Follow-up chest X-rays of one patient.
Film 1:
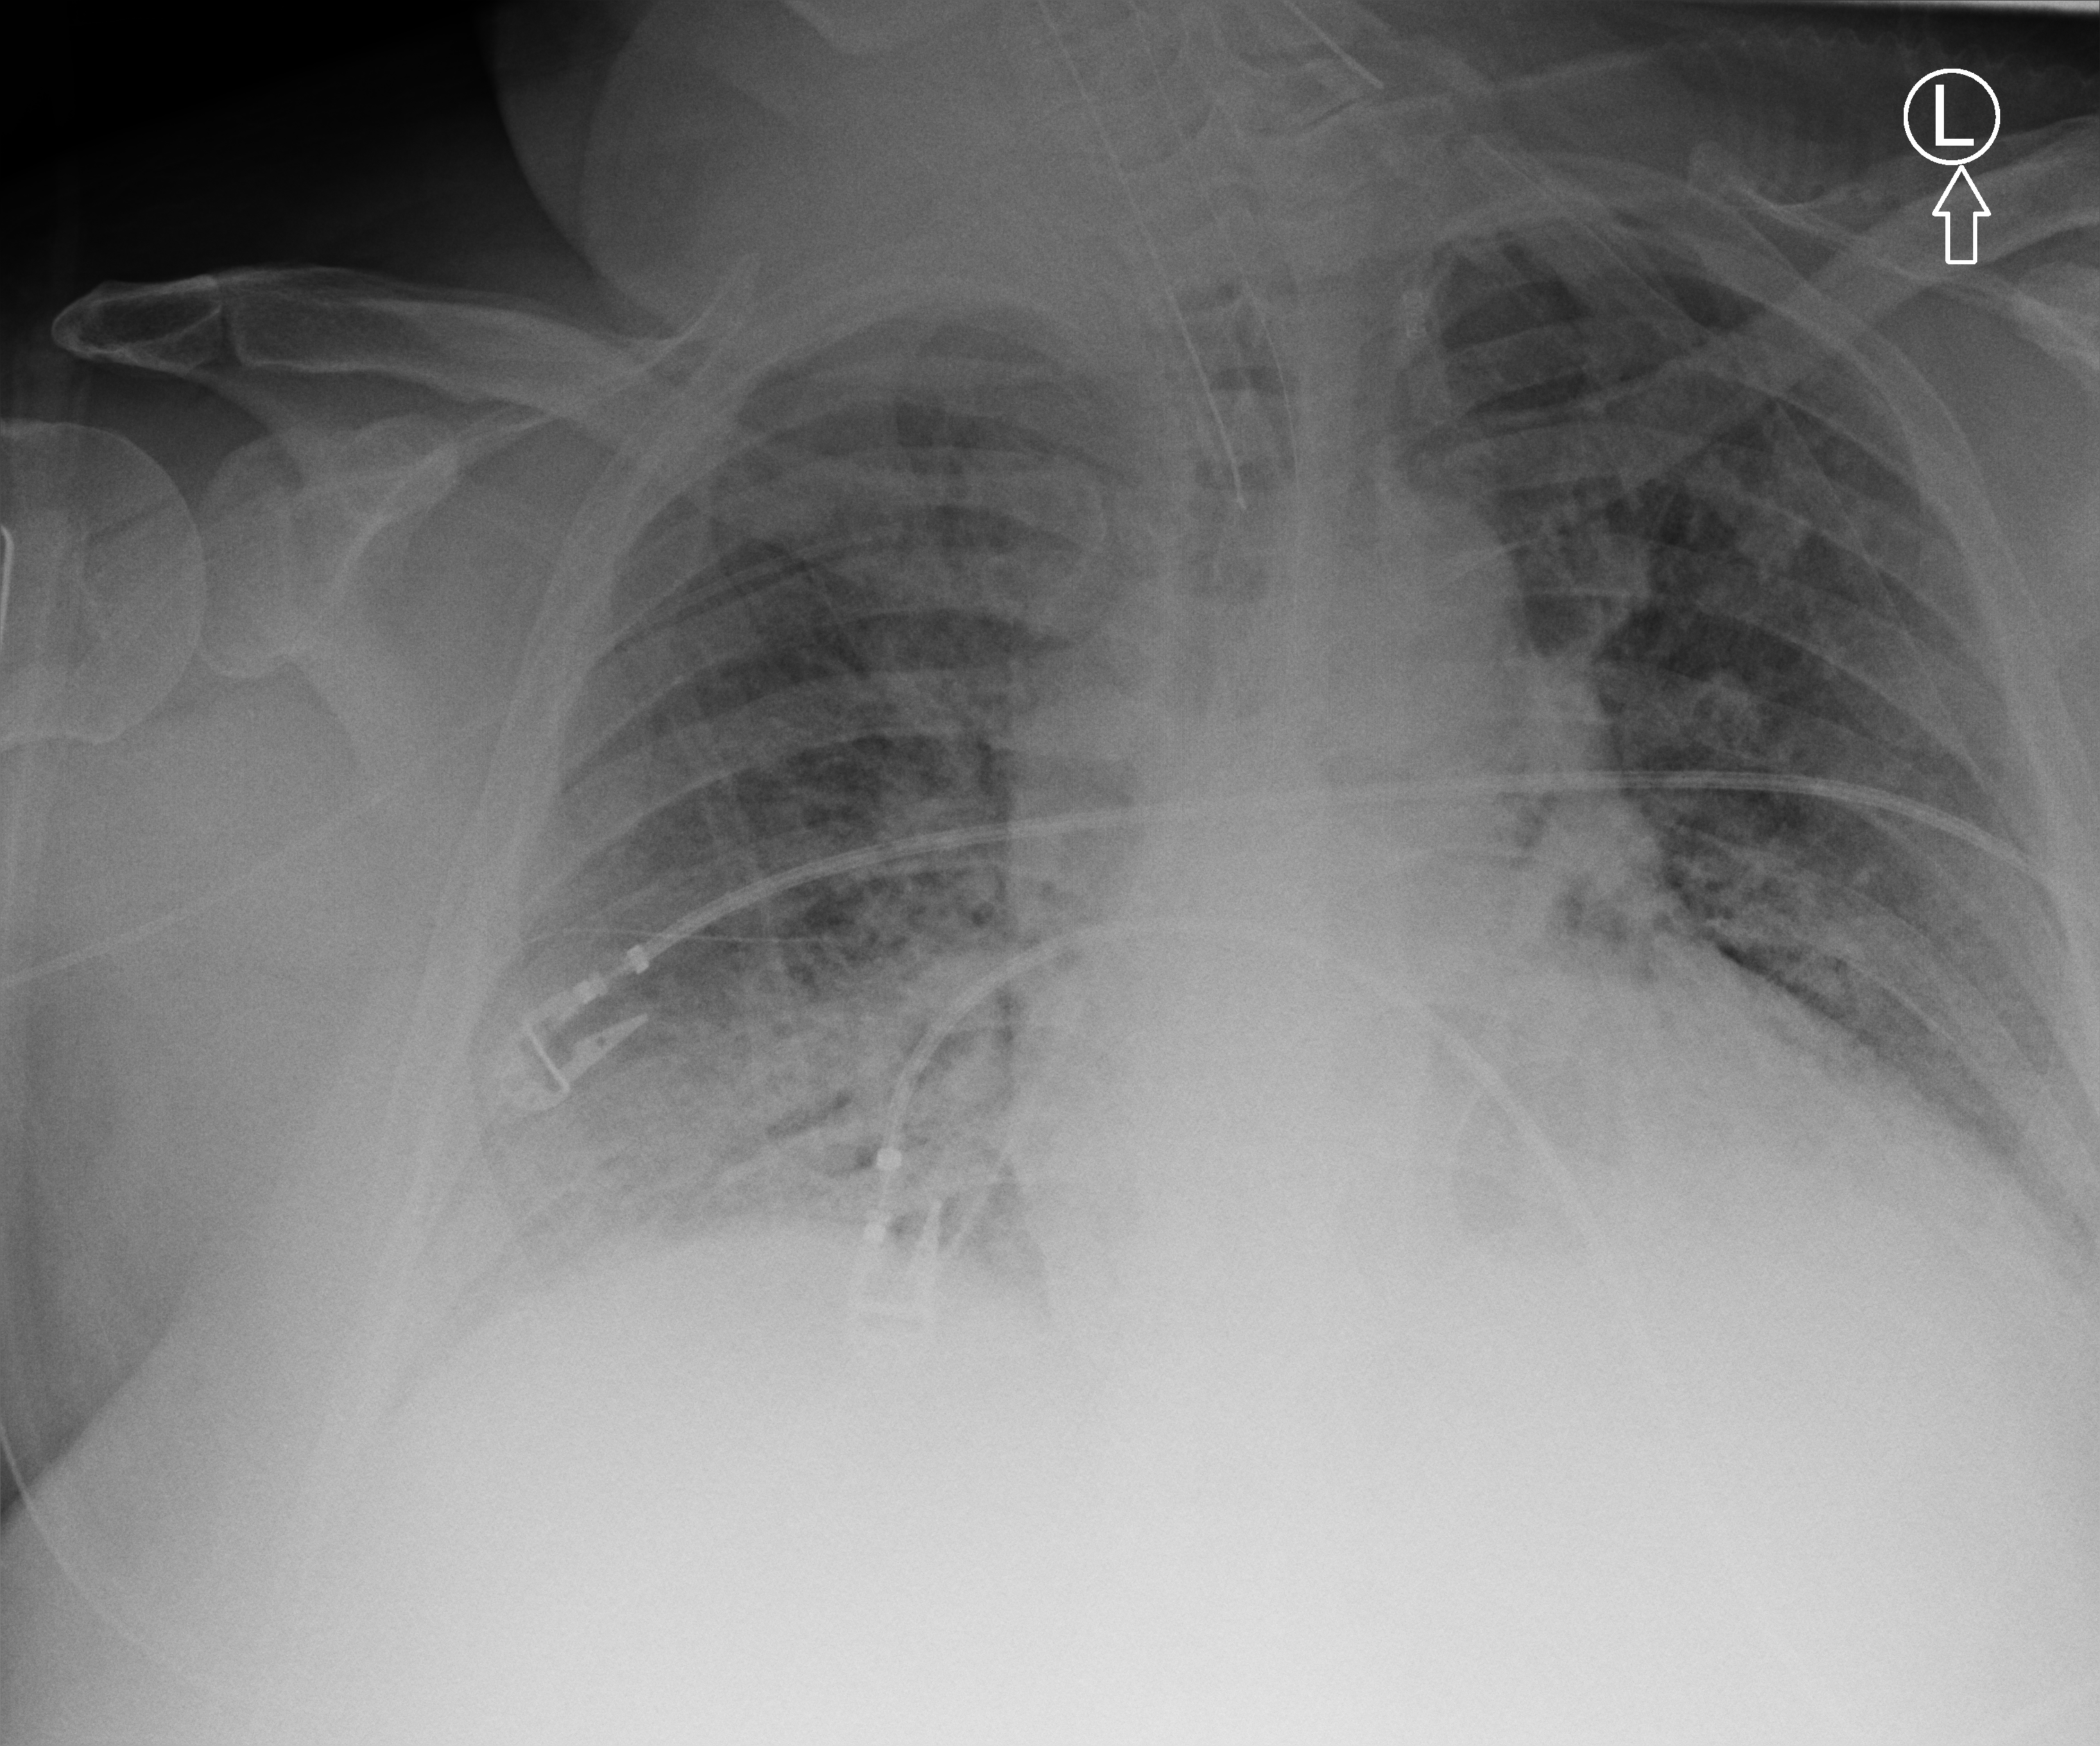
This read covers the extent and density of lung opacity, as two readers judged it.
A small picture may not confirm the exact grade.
Right lung: mixed opacity, mostly consolidation, involving over 75%. Left lung: mixed opacity, mostly ground-glass, involving 51–100% (readers differ).
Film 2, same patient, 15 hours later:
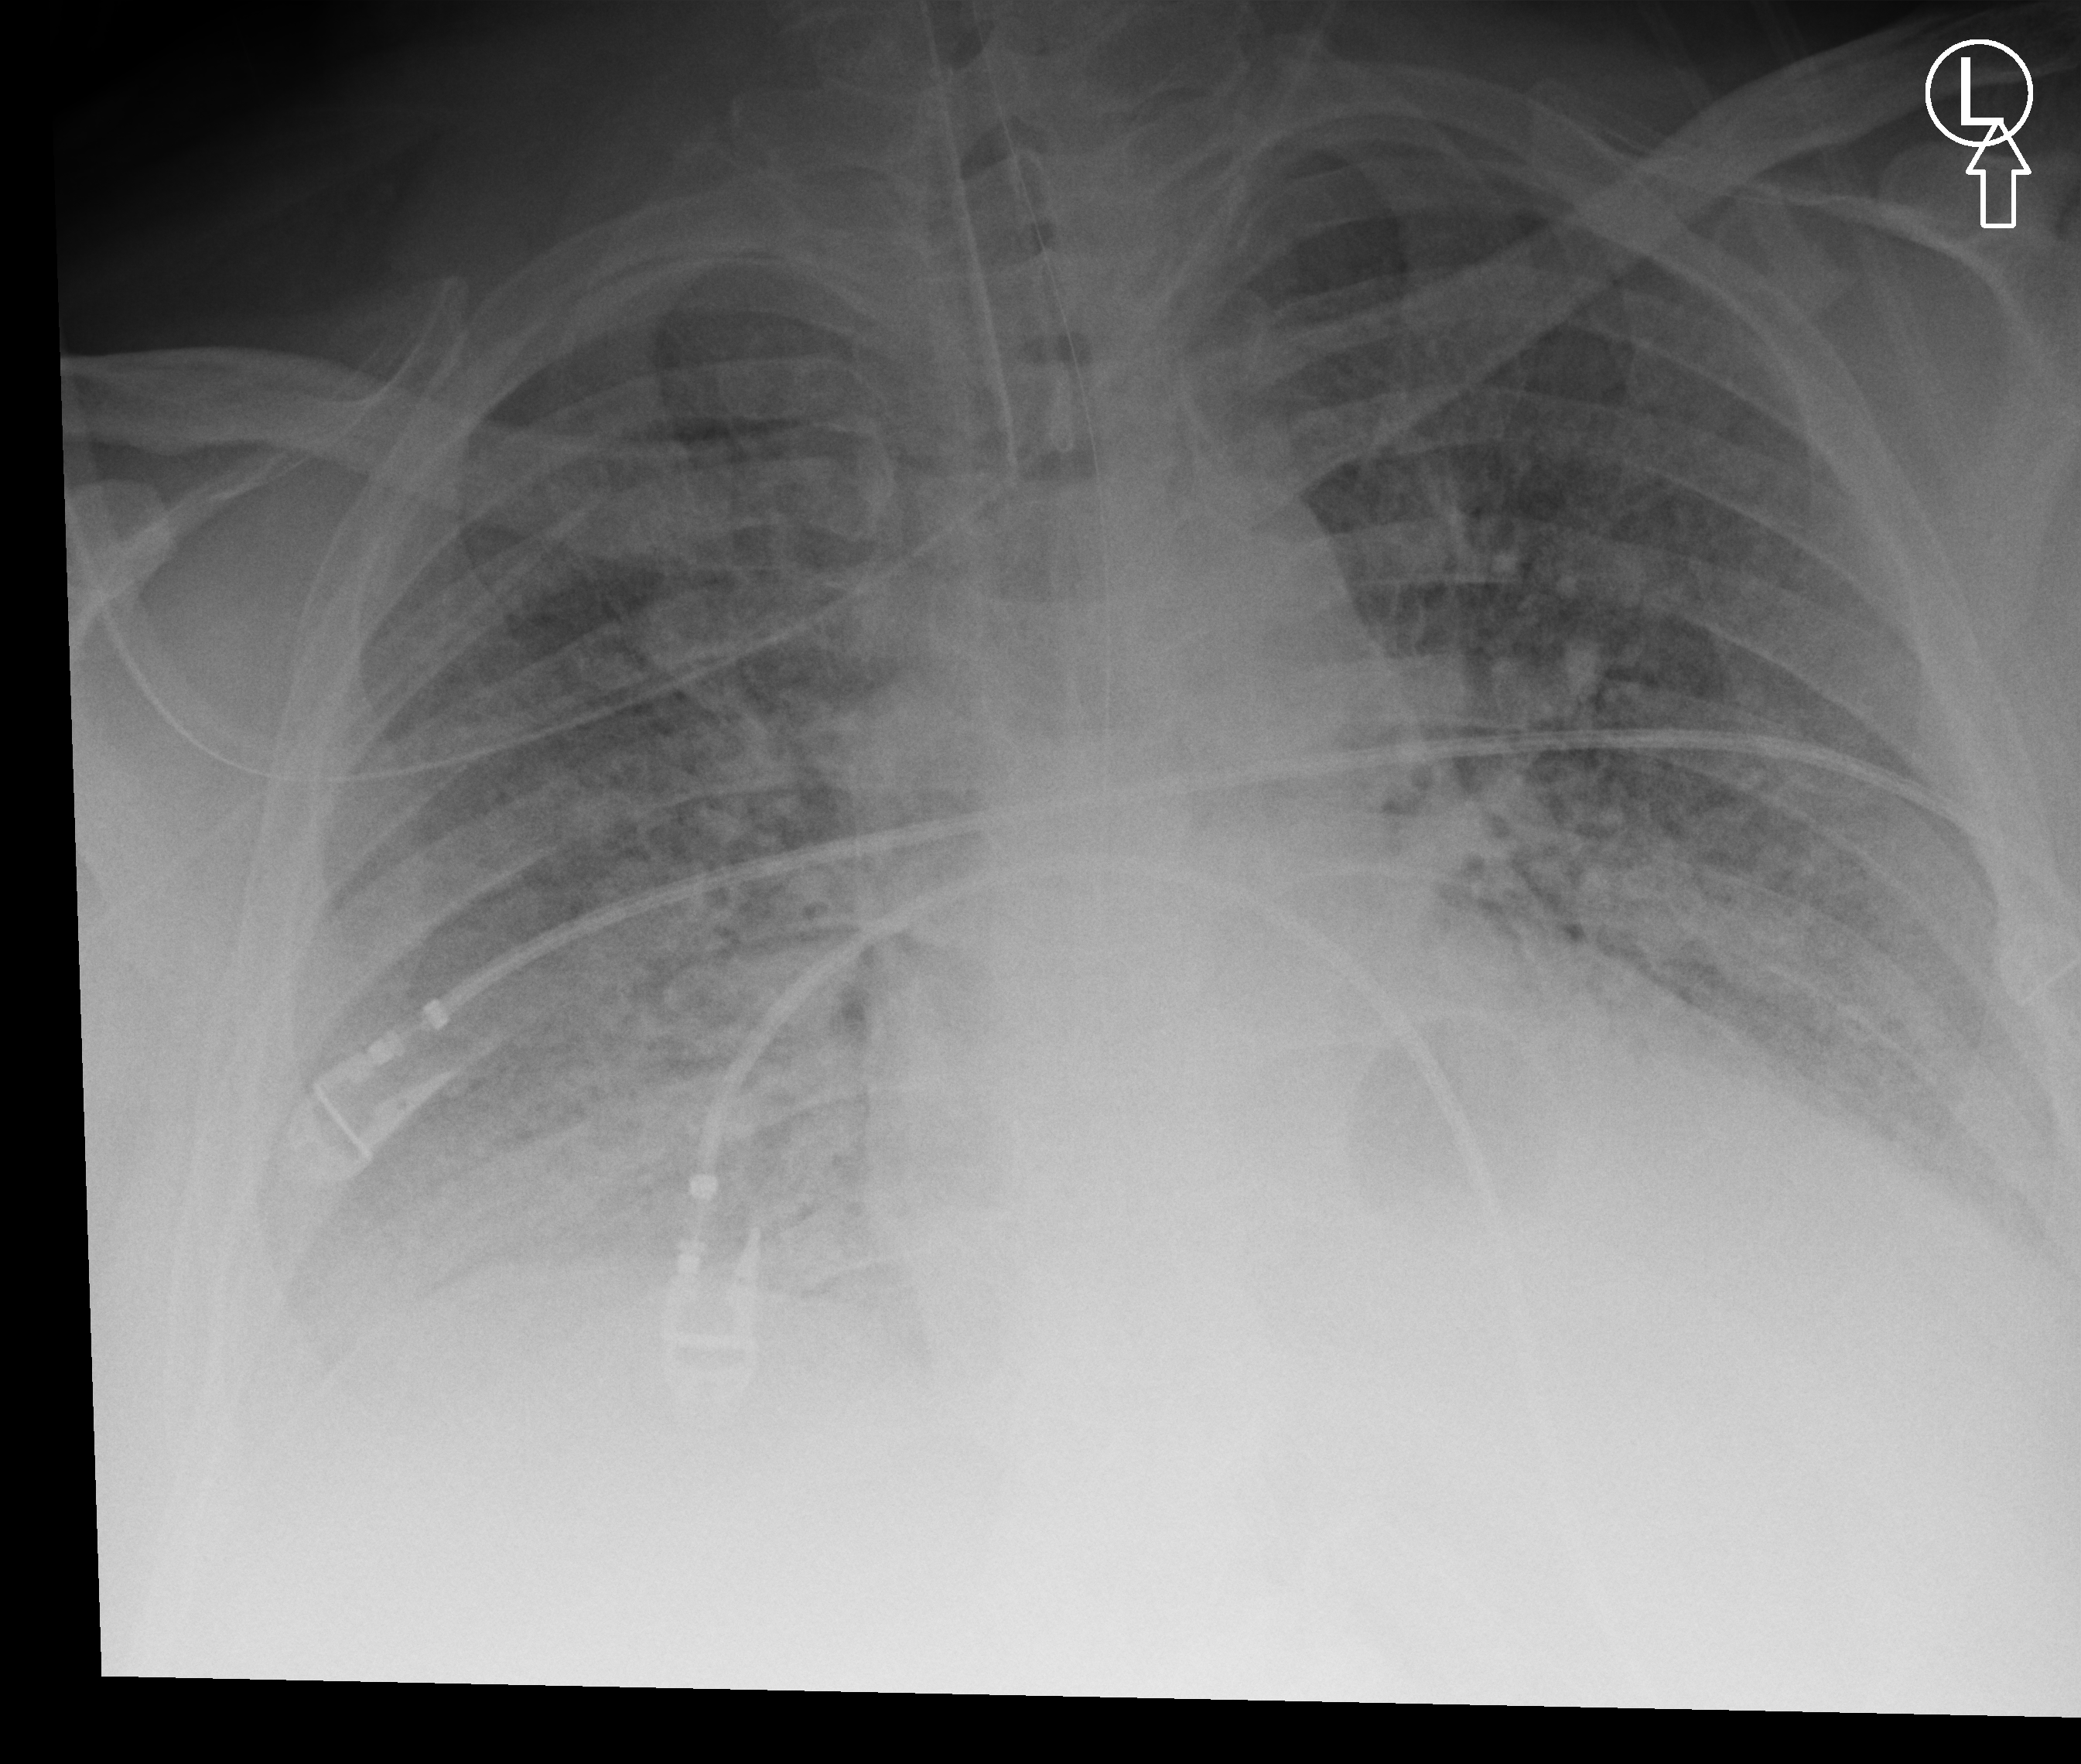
Right lung: one reader saw the densest grade of opacity (grade 4, white-out), involving over 75%; the other saw mixed opacity, mostly consolidation, involving over 75%. Left lung: mixed opacity, mostly consolidation, involving 51–100% (readers differ).
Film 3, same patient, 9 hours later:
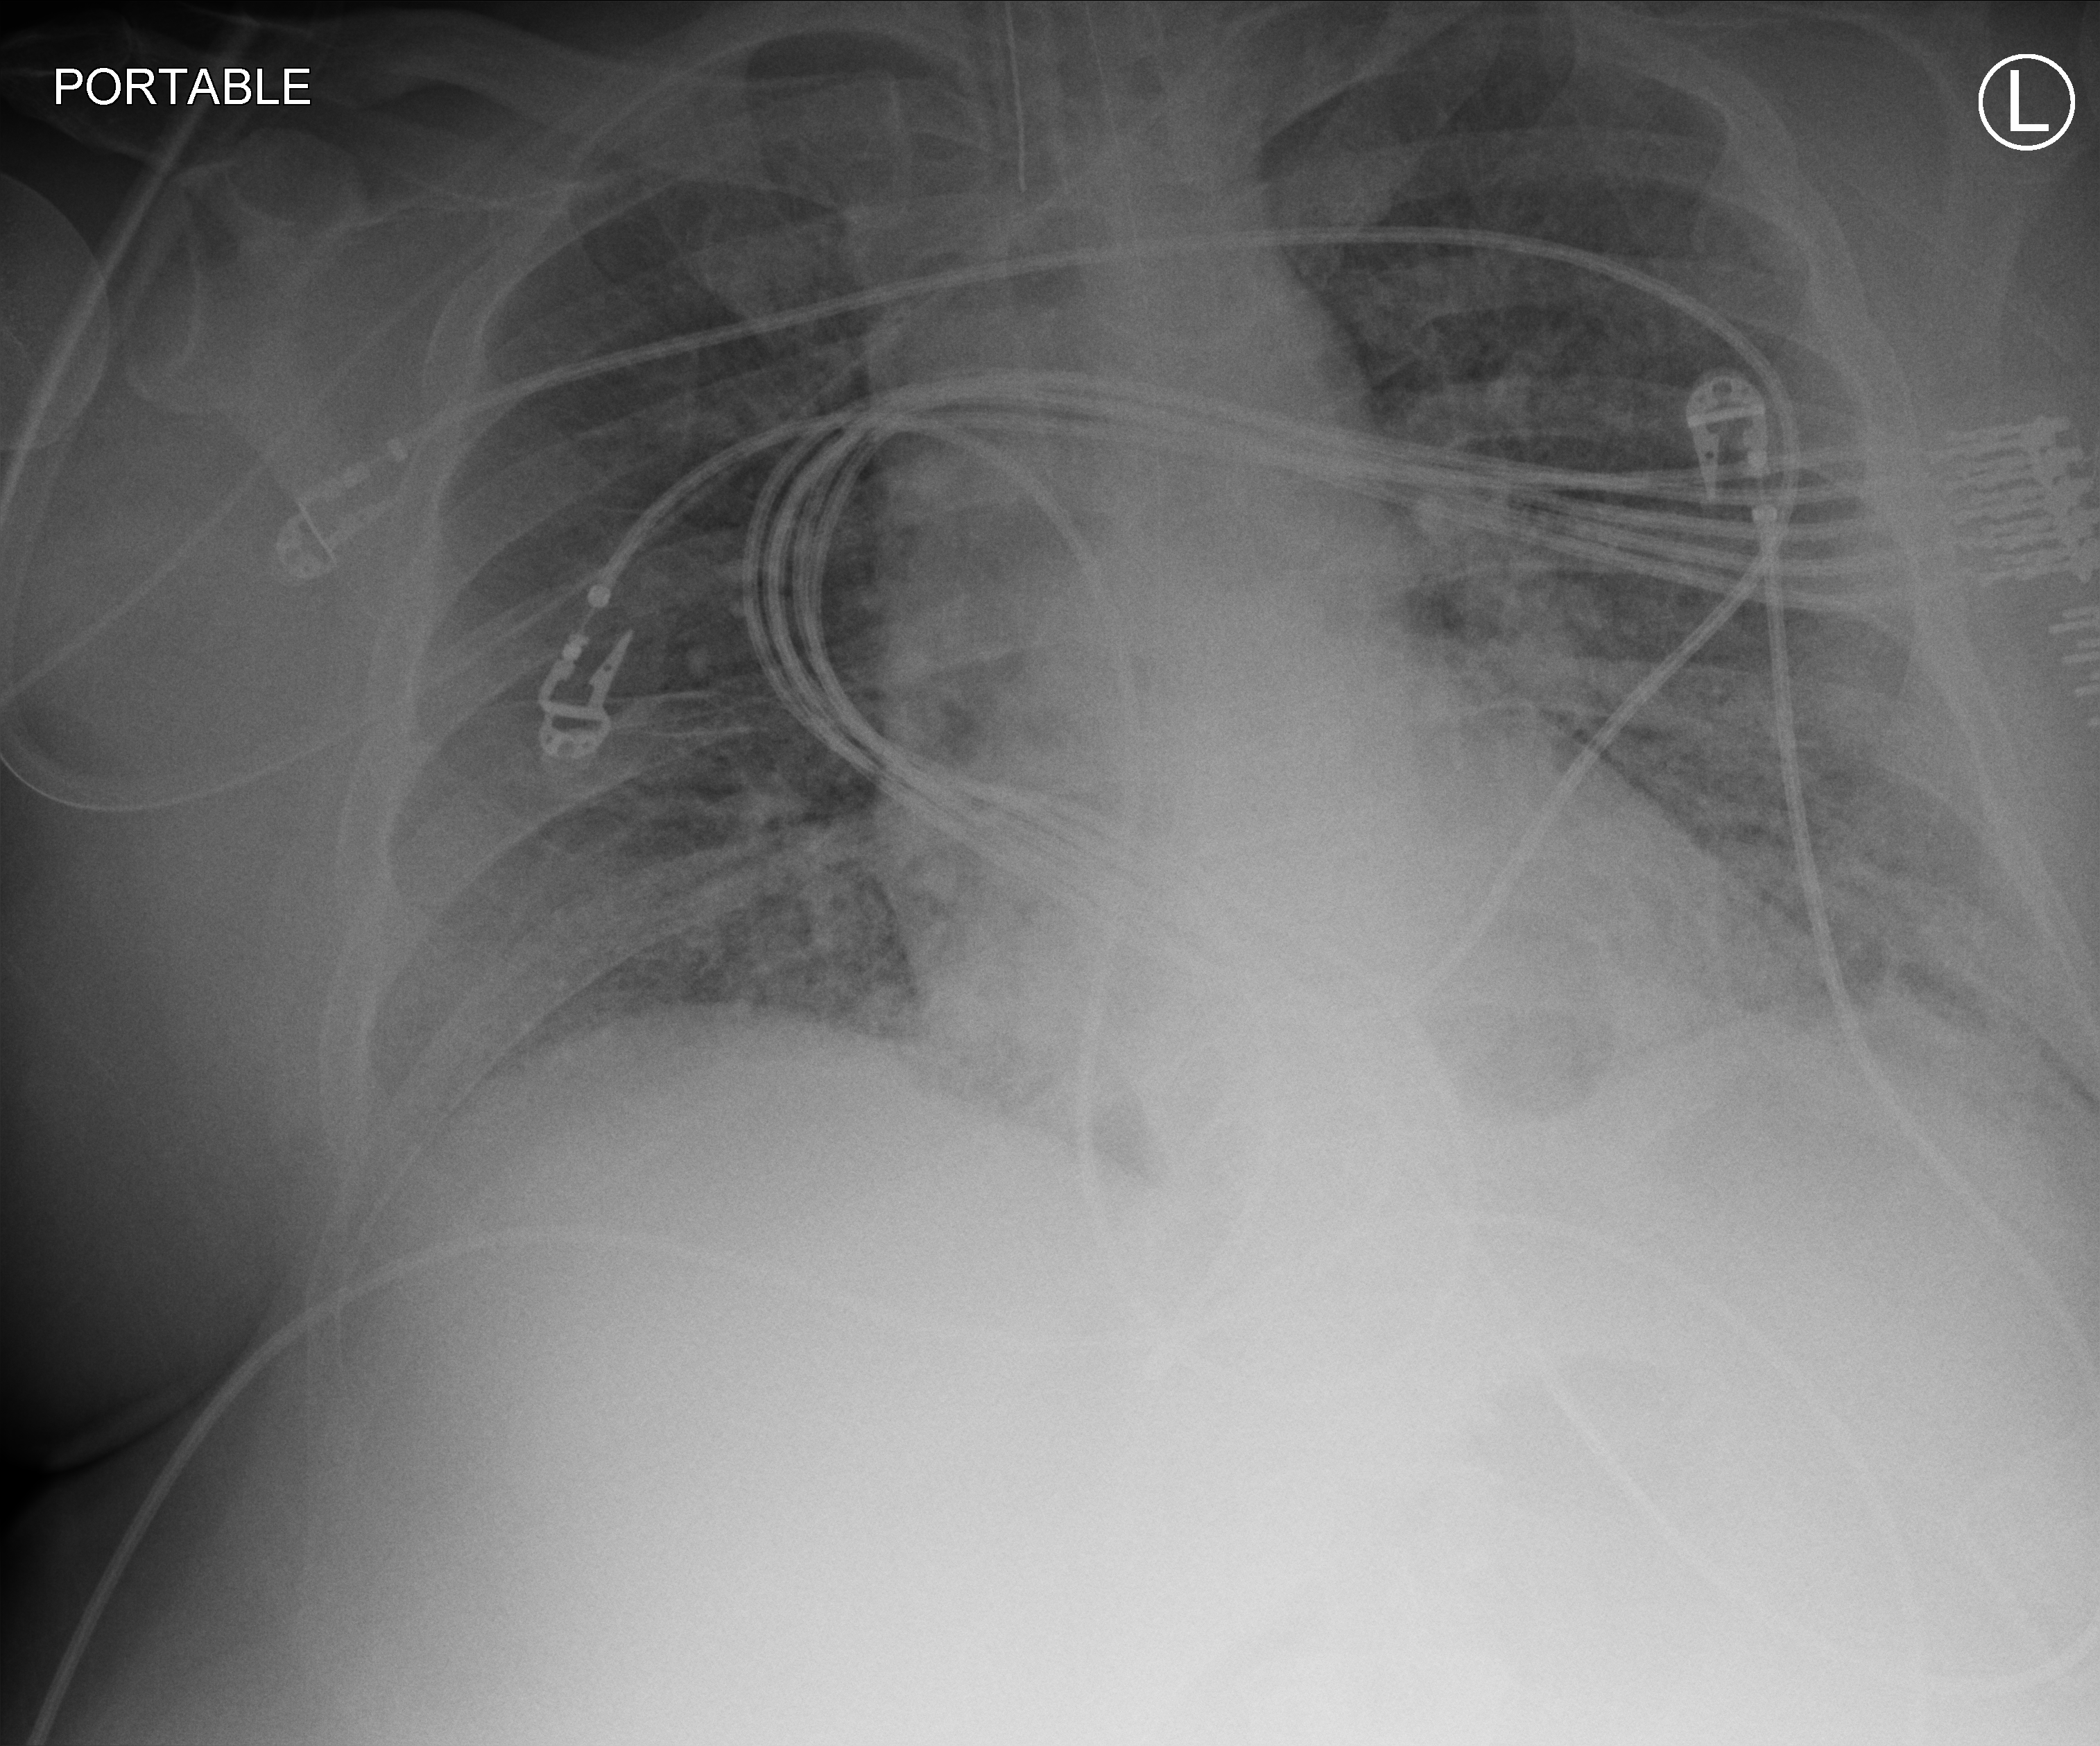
Right lung: ground-glass opacity, involving 51–75%. Left lung: mixed opacity, mostly ground-glass, involving 51–75%.
Mean total extent fell from 7.5 of 8 on the first film to 6 on the last.